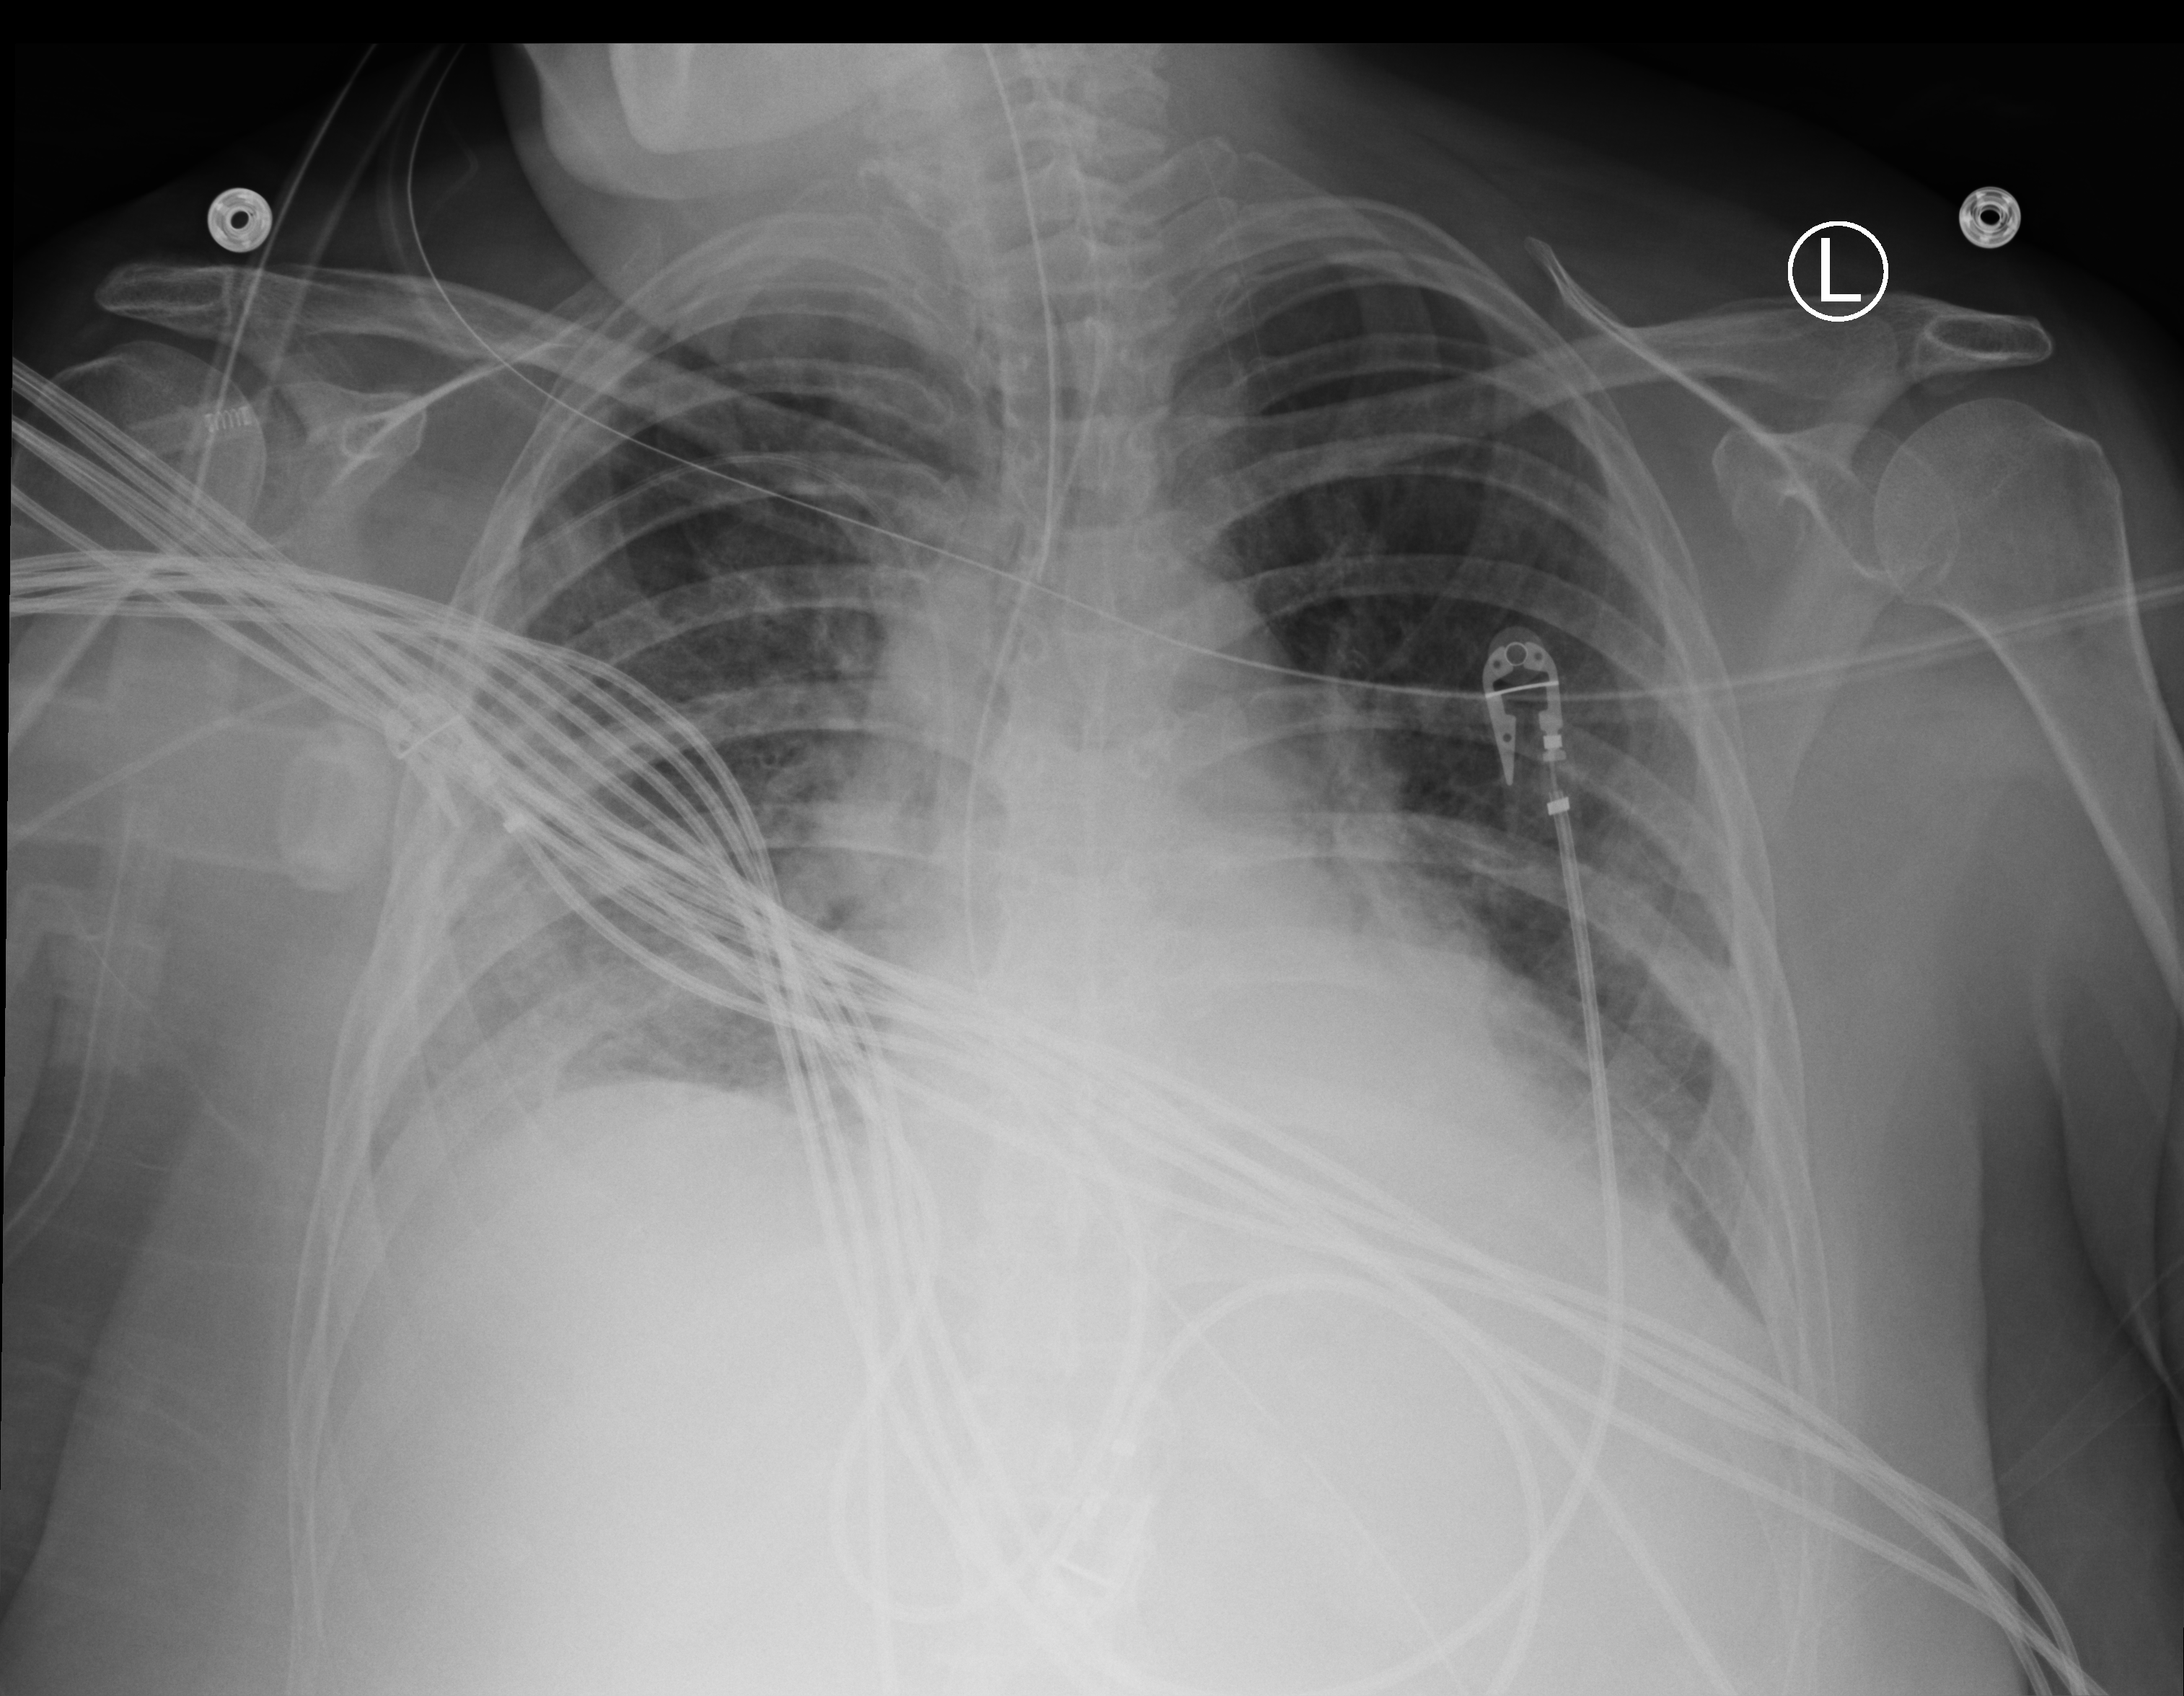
Chest X-ray, frontal view.
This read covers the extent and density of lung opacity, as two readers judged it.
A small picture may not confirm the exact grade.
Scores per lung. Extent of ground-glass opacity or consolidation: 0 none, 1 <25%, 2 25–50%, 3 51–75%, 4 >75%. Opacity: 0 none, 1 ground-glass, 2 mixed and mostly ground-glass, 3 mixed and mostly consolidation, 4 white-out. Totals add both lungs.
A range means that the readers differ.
Right lung extent 3, opacity 1; left lung extent 2–3, opacity 1–2. Mean totals: extent 5.5 of 8, opacity 2.5 of 8.